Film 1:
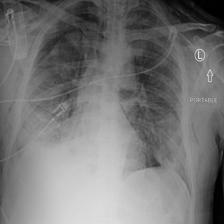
Chest X-ray, frontal view.
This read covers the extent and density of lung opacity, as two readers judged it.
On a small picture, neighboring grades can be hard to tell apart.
Right lung: mixed opacity, mostly consolidation, involving over 75%. Left lung: mixed opacity, mostly ground-glass, involving over 75%.
Note: moderate right pneumothorax.
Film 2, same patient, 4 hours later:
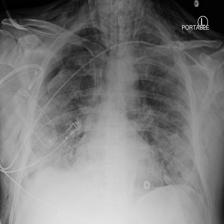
Right lung: mixed opacity, mostly consolidation, involving over 75%. Left lung: mixed opacity, mostly ground-glass, involving over 75%.
Note: moderate right pneumothorax.
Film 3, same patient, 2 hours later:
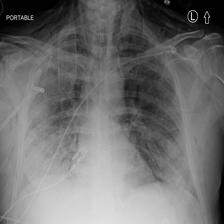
Right lung: mixed opacity, mostly ground-glass, involving over 75%. Left lung: mixed opacity, mostly ground-glass, involving over 75%.
Note: moderate right pneumothorax.
The first and last films have the same mean total extent, 8 of 8.